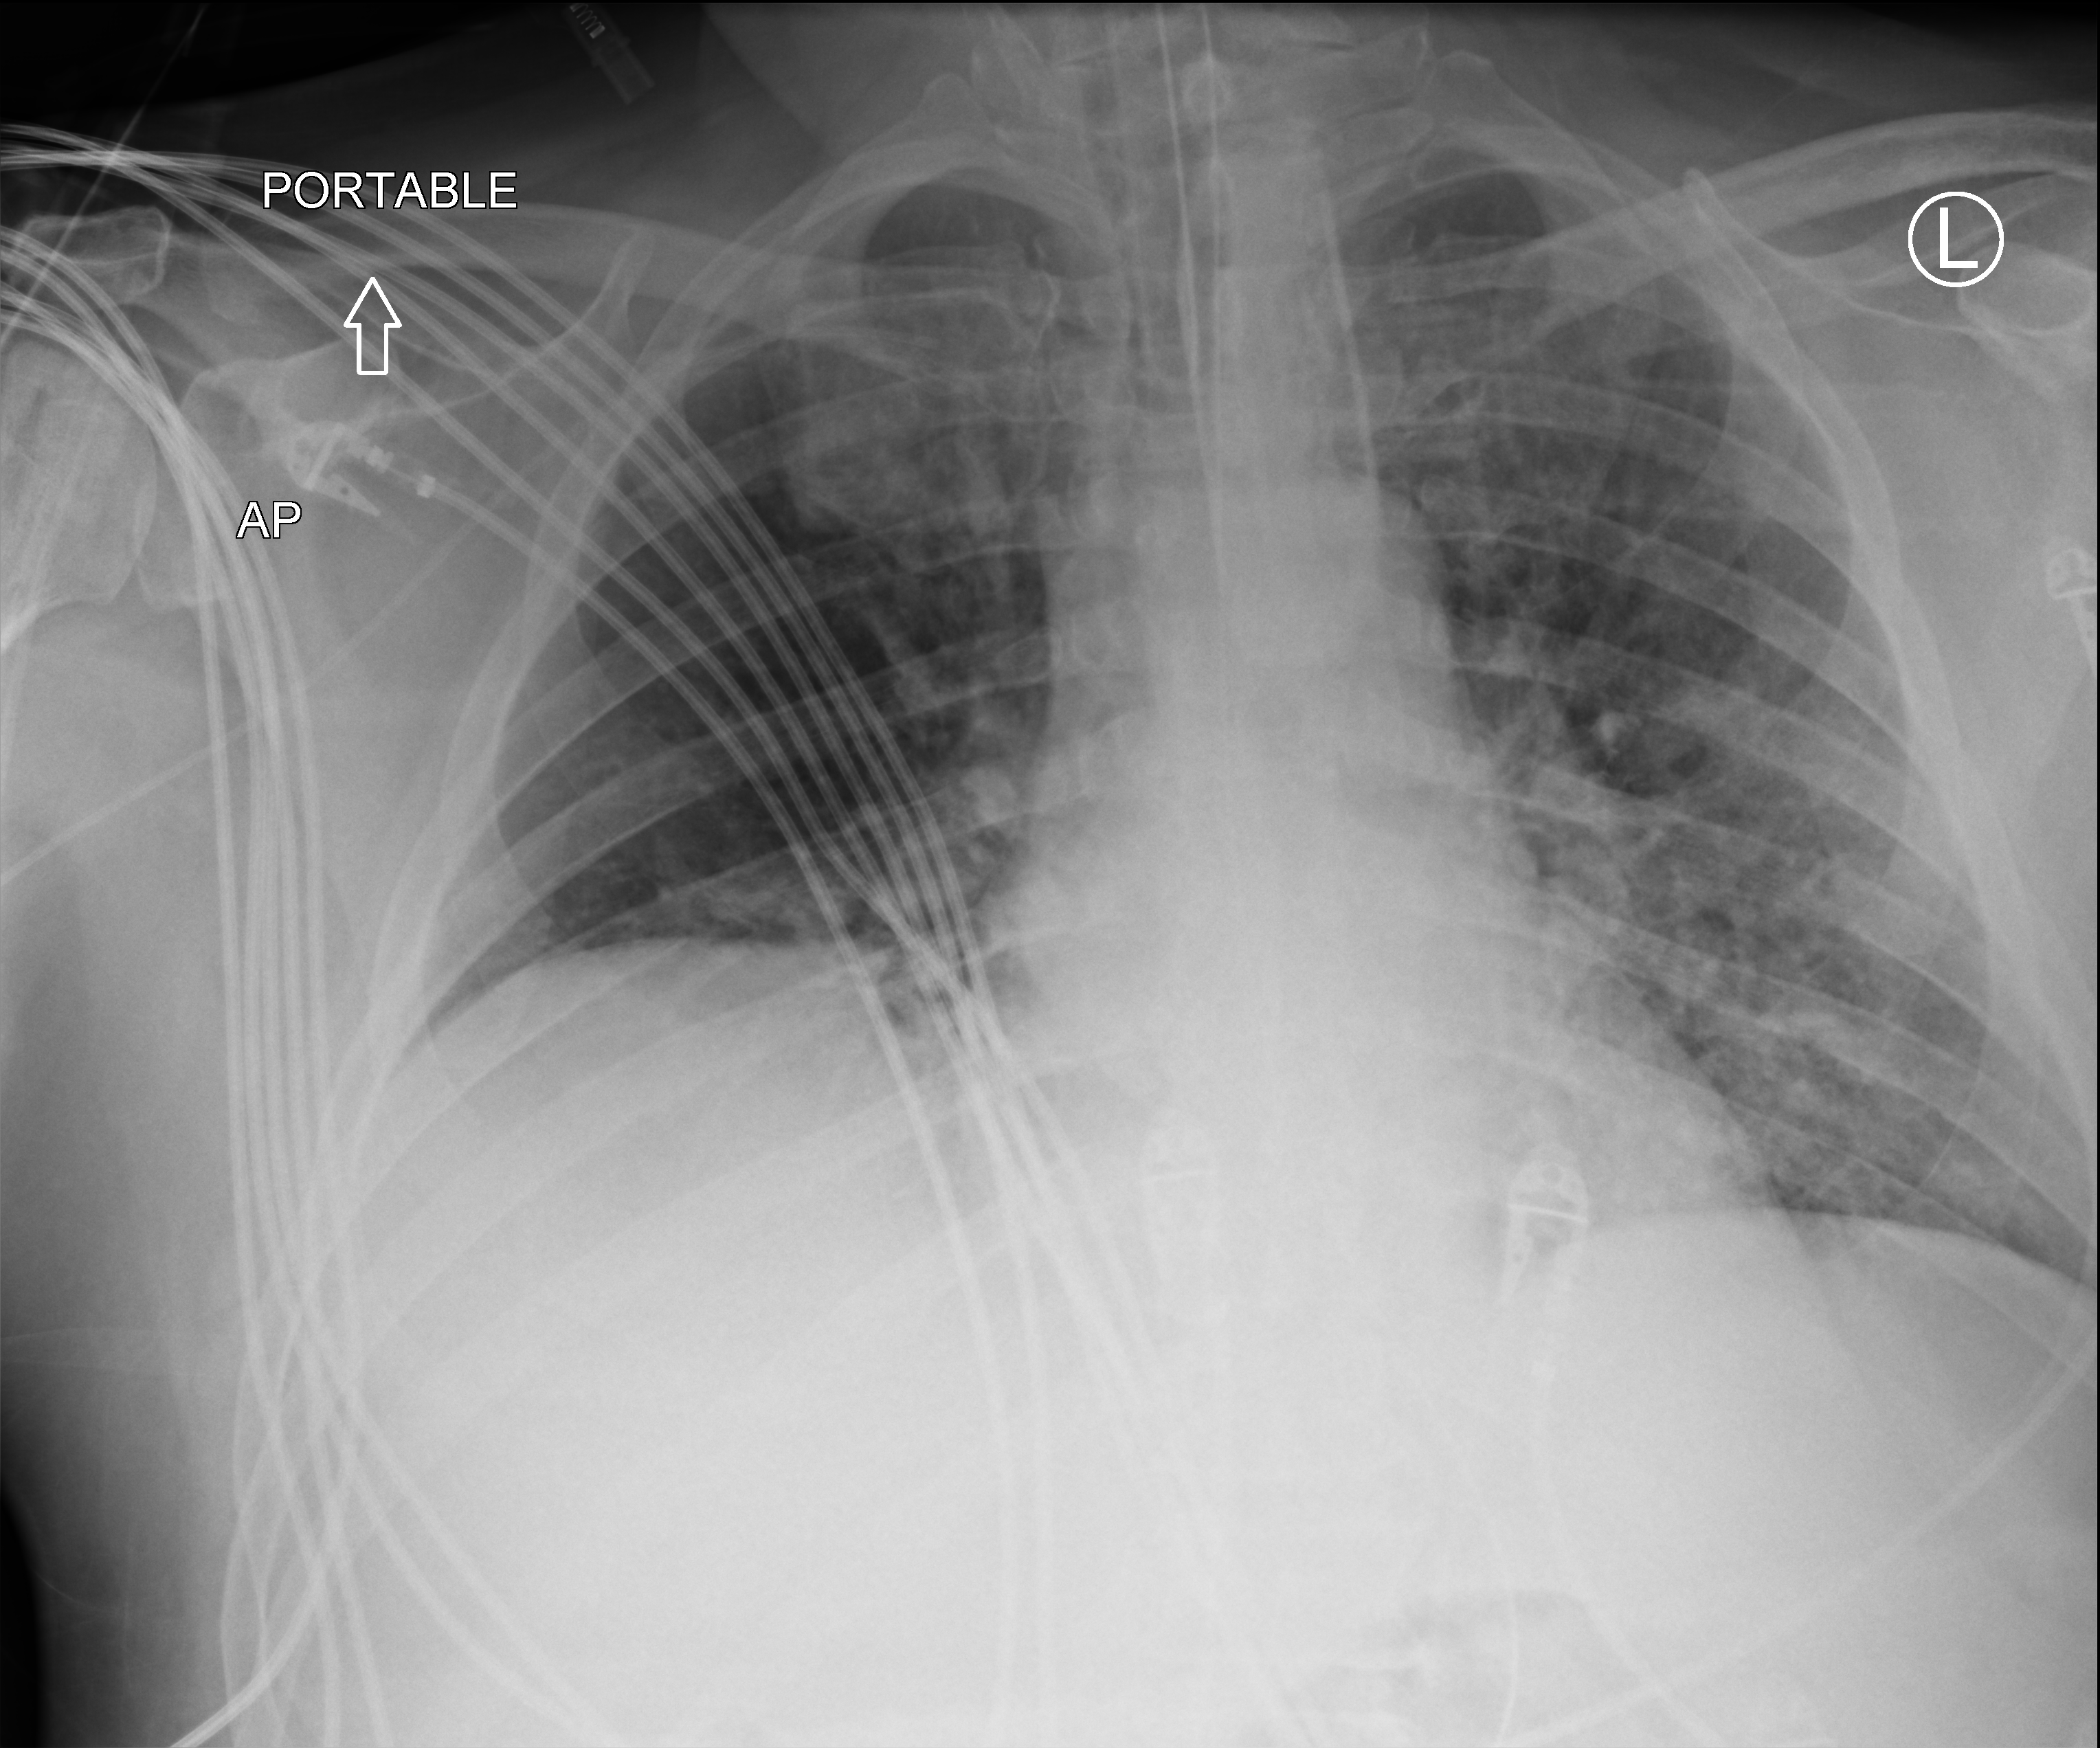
Chest X-ray, frontal view.
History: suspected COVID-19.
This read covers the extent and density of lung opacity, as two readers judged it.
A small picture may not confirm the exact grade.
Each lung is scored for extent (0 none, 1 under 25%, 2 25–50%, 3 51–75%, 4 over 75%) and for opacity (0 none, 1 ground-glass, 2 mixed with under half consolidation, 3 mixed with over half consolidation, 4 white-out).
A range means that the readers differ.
Right lung extent 1–2, opacity 1; left lung extent 2–3, opacity 1. Mean totals: extent 4 of 8, opacity 2 of 8.